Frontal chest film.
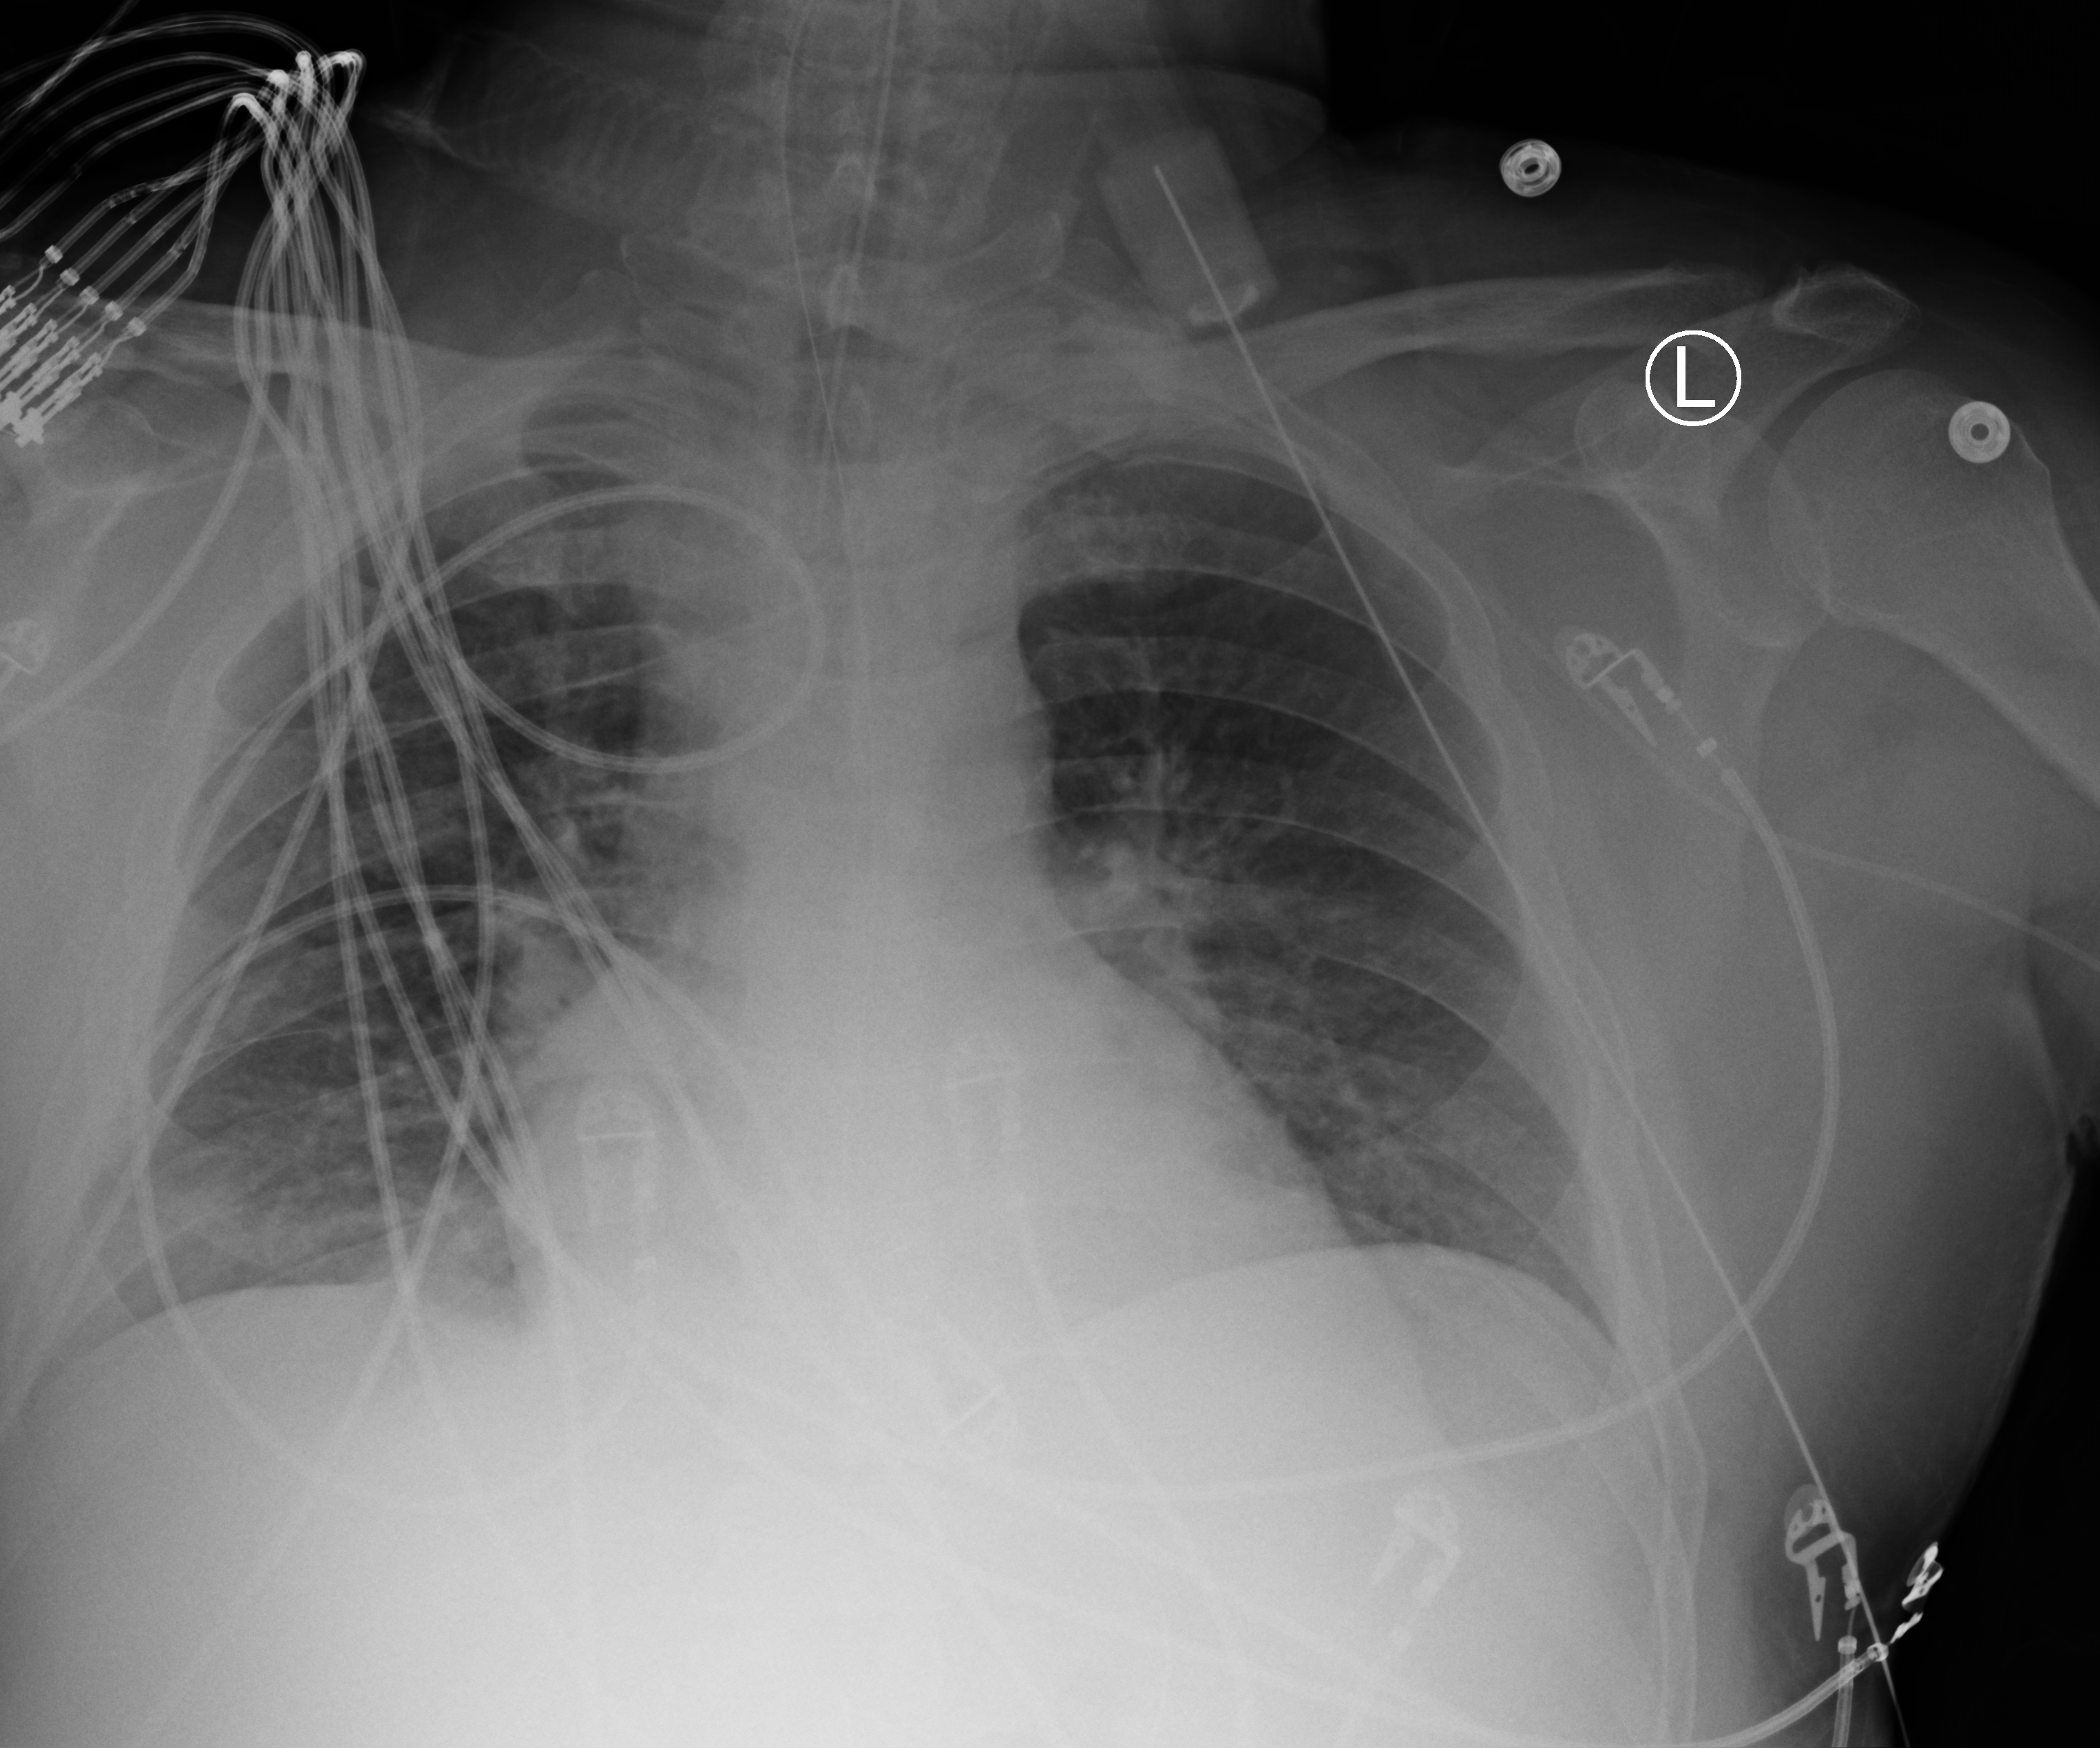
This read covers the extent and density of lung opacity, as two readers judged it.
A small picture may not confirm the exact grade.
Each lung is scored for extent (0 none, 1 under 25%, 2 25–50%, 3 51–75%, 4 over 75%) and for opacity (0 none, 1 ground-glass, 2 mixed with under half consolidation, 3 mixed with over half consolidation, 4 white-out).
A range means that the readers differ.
Right lung extent 1–2, opacity 1–2; left lung extent 1, opacity 2. Mean totals: extent 2.5 of 8, opacity 3.5 of 8.